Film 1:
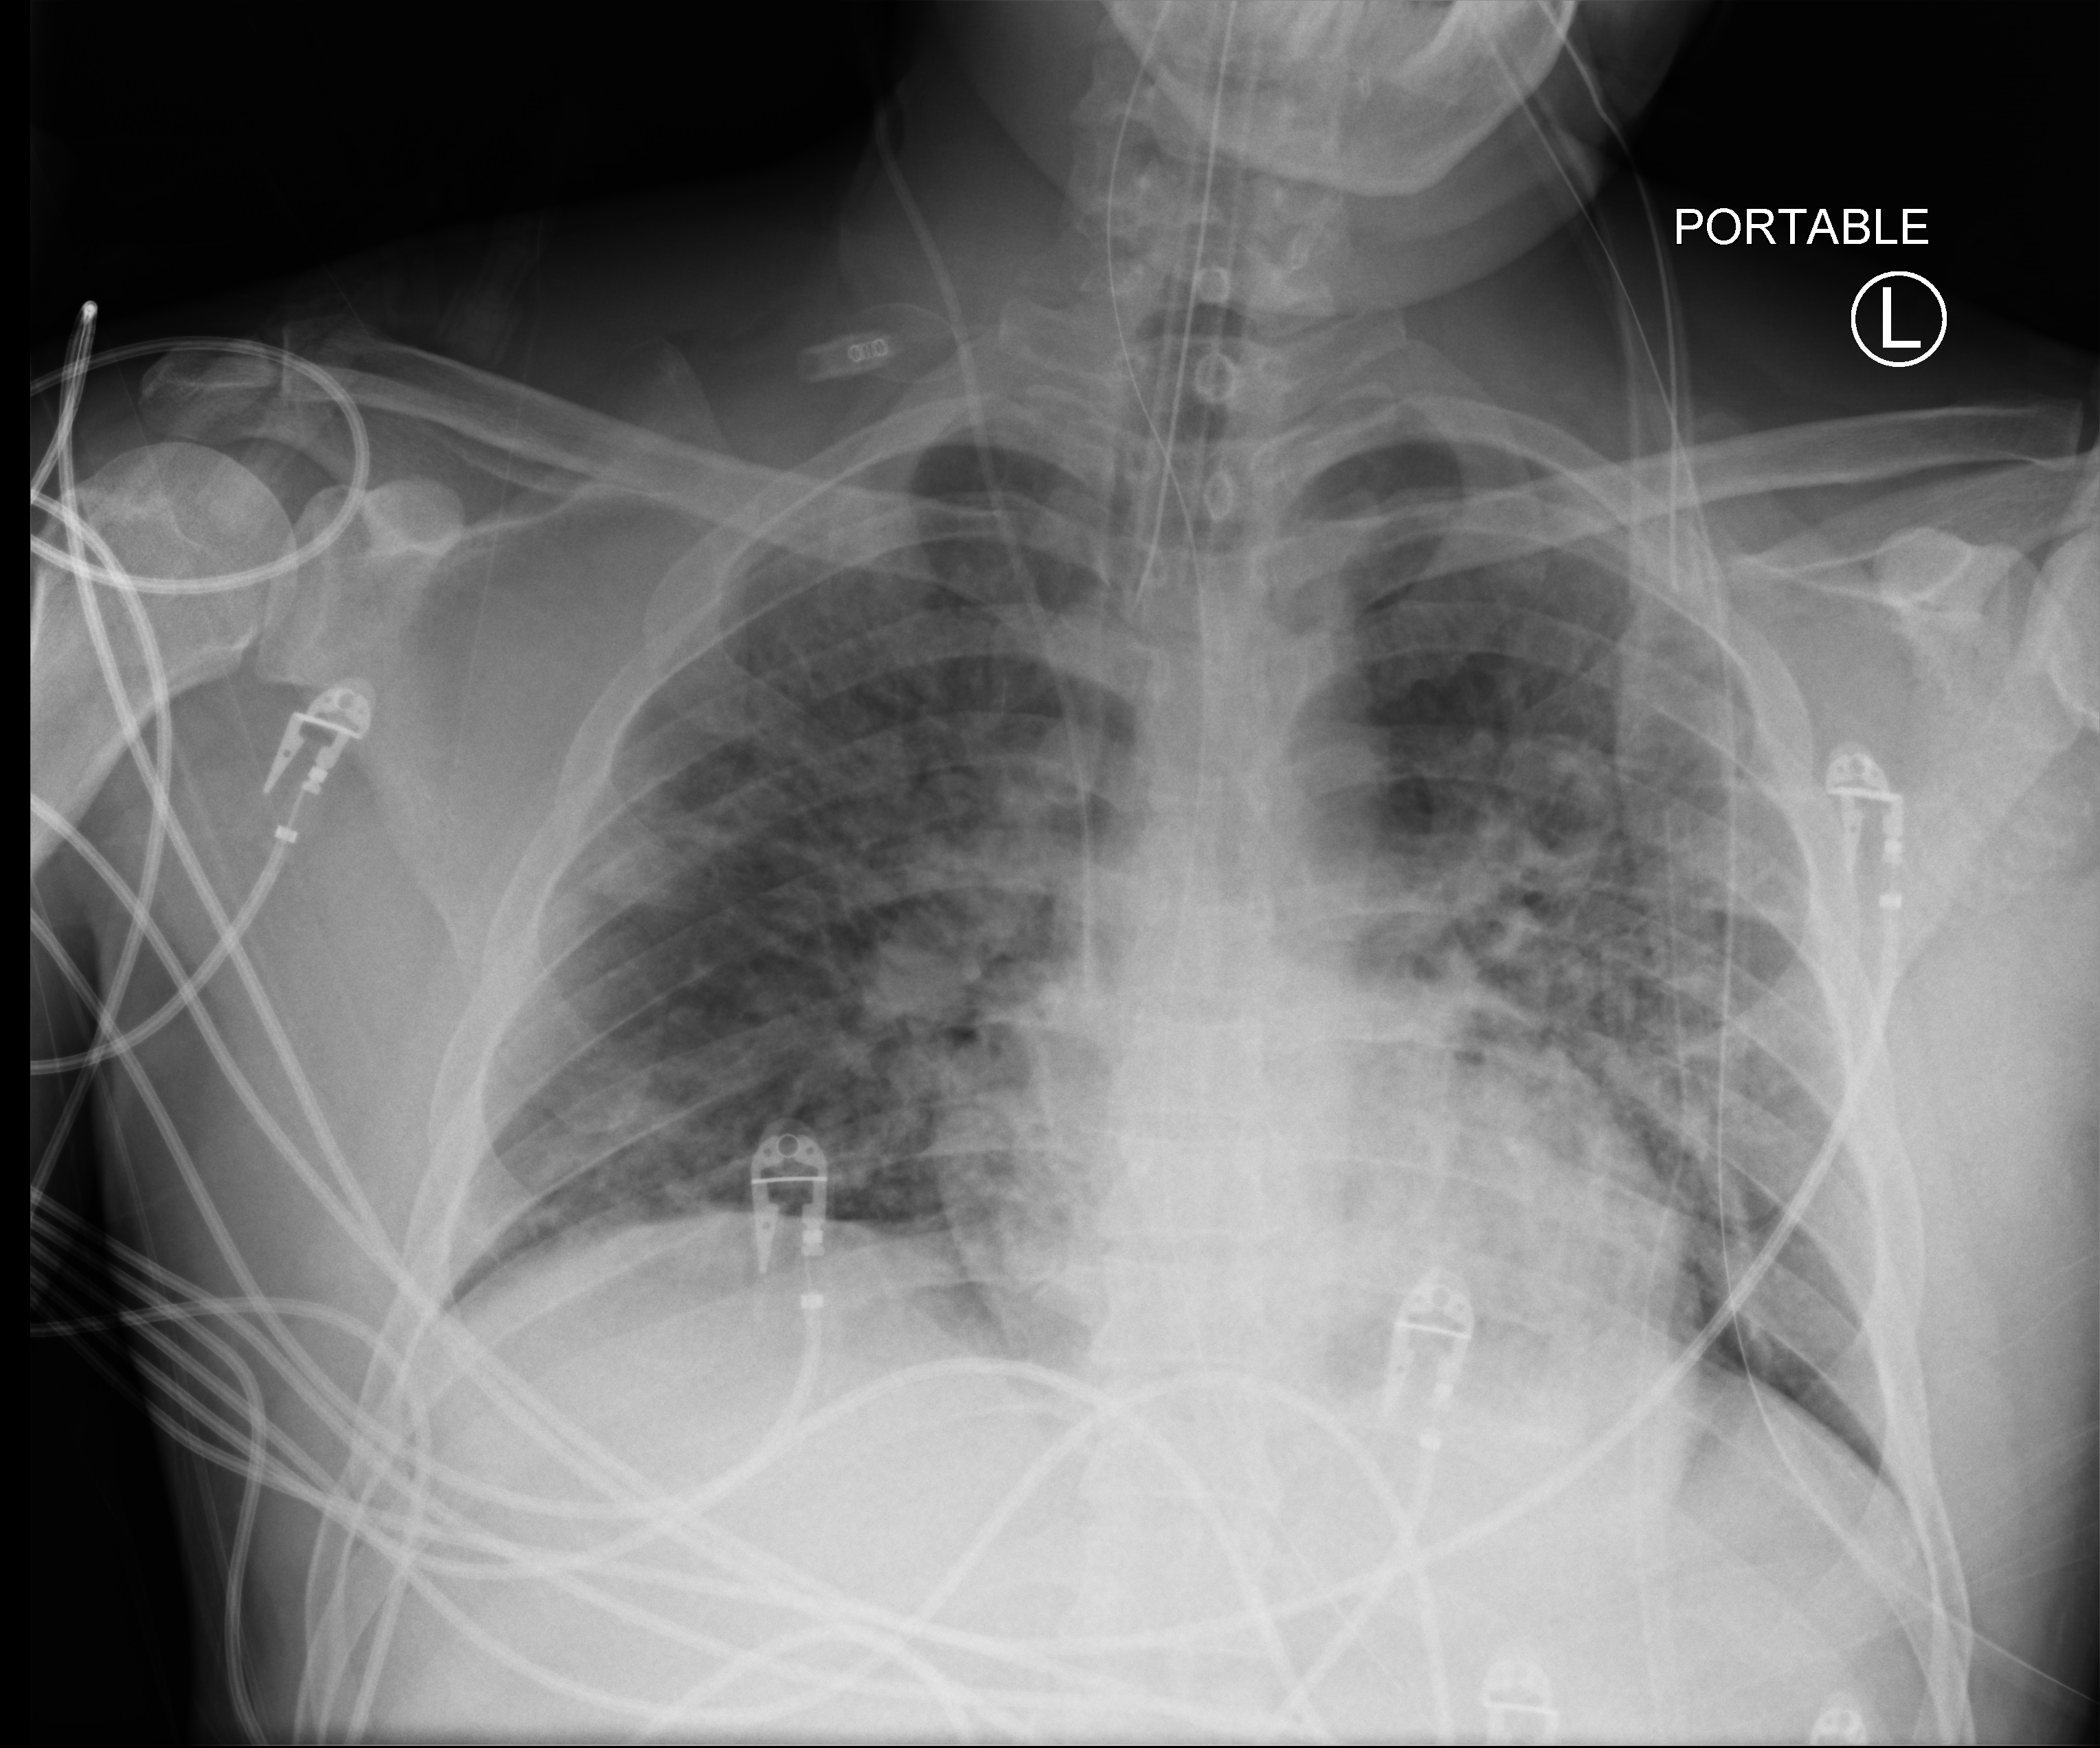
Chest X-ray, frontal view.
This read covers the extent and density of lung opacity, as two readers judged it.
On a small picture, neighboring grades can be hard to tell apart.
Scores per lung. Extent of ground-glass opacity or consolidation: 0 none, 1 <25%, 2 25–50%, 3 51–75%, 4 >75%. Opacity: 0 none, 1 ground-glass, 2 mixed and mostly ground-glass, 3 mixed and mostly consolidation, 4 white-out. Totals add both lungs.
Reader 1: extent right 3, left 3 (total 6); opacity right 1, left 1 (total 2).
Reader 2: extent right 4, left 4 (total 8); opacity right 1, left 2 (total 3).
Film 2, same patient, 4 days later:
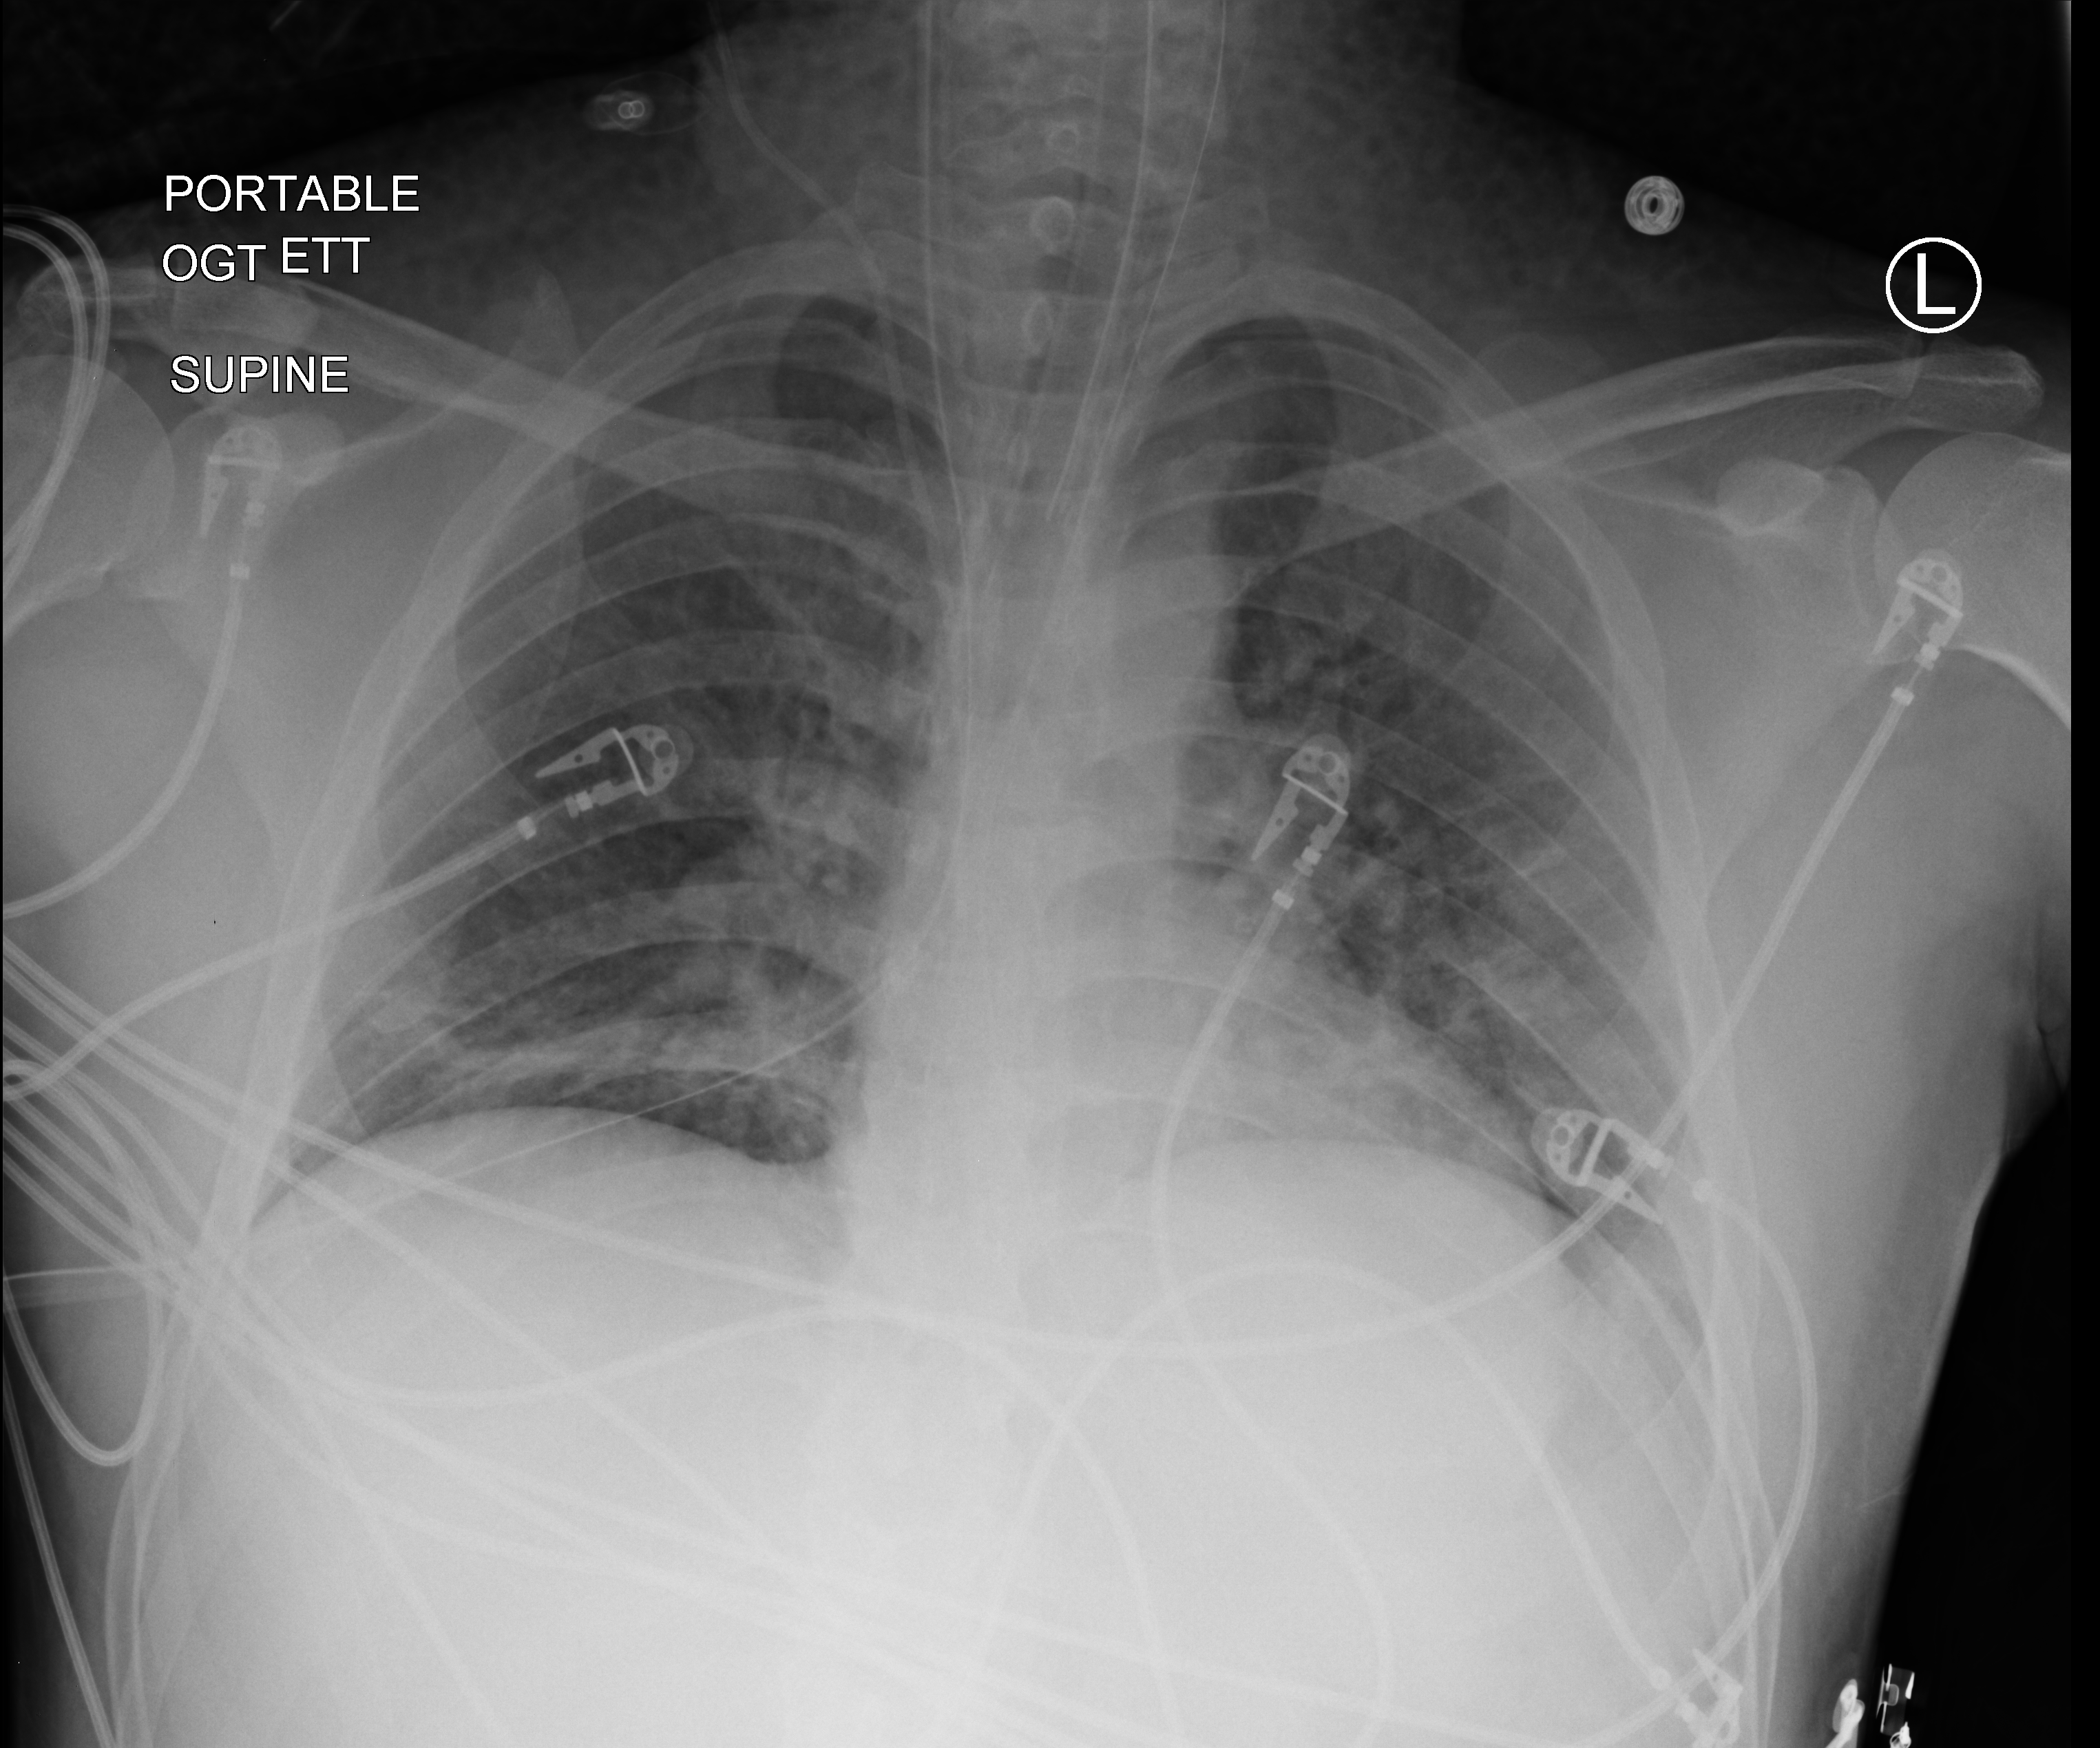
Reader 1: extent right 2, left 2 (total 4); opacity right 1, left 1 (total 2).
Reader 2: extent right 1, left 2 (total 3); opacity right 2, left 1 (total 3).
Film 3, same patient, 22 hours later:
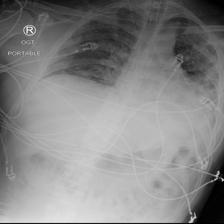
Reader 1: extent right 1, left 4 (total 5); opacity right 1, left 2 (total 3).
Reader 2: extent right 1, left 4 (total 5); opacity right 1, left 2 (total 3).
Mean total extent fell from 7 of 8 on the first film to 5 on the last.